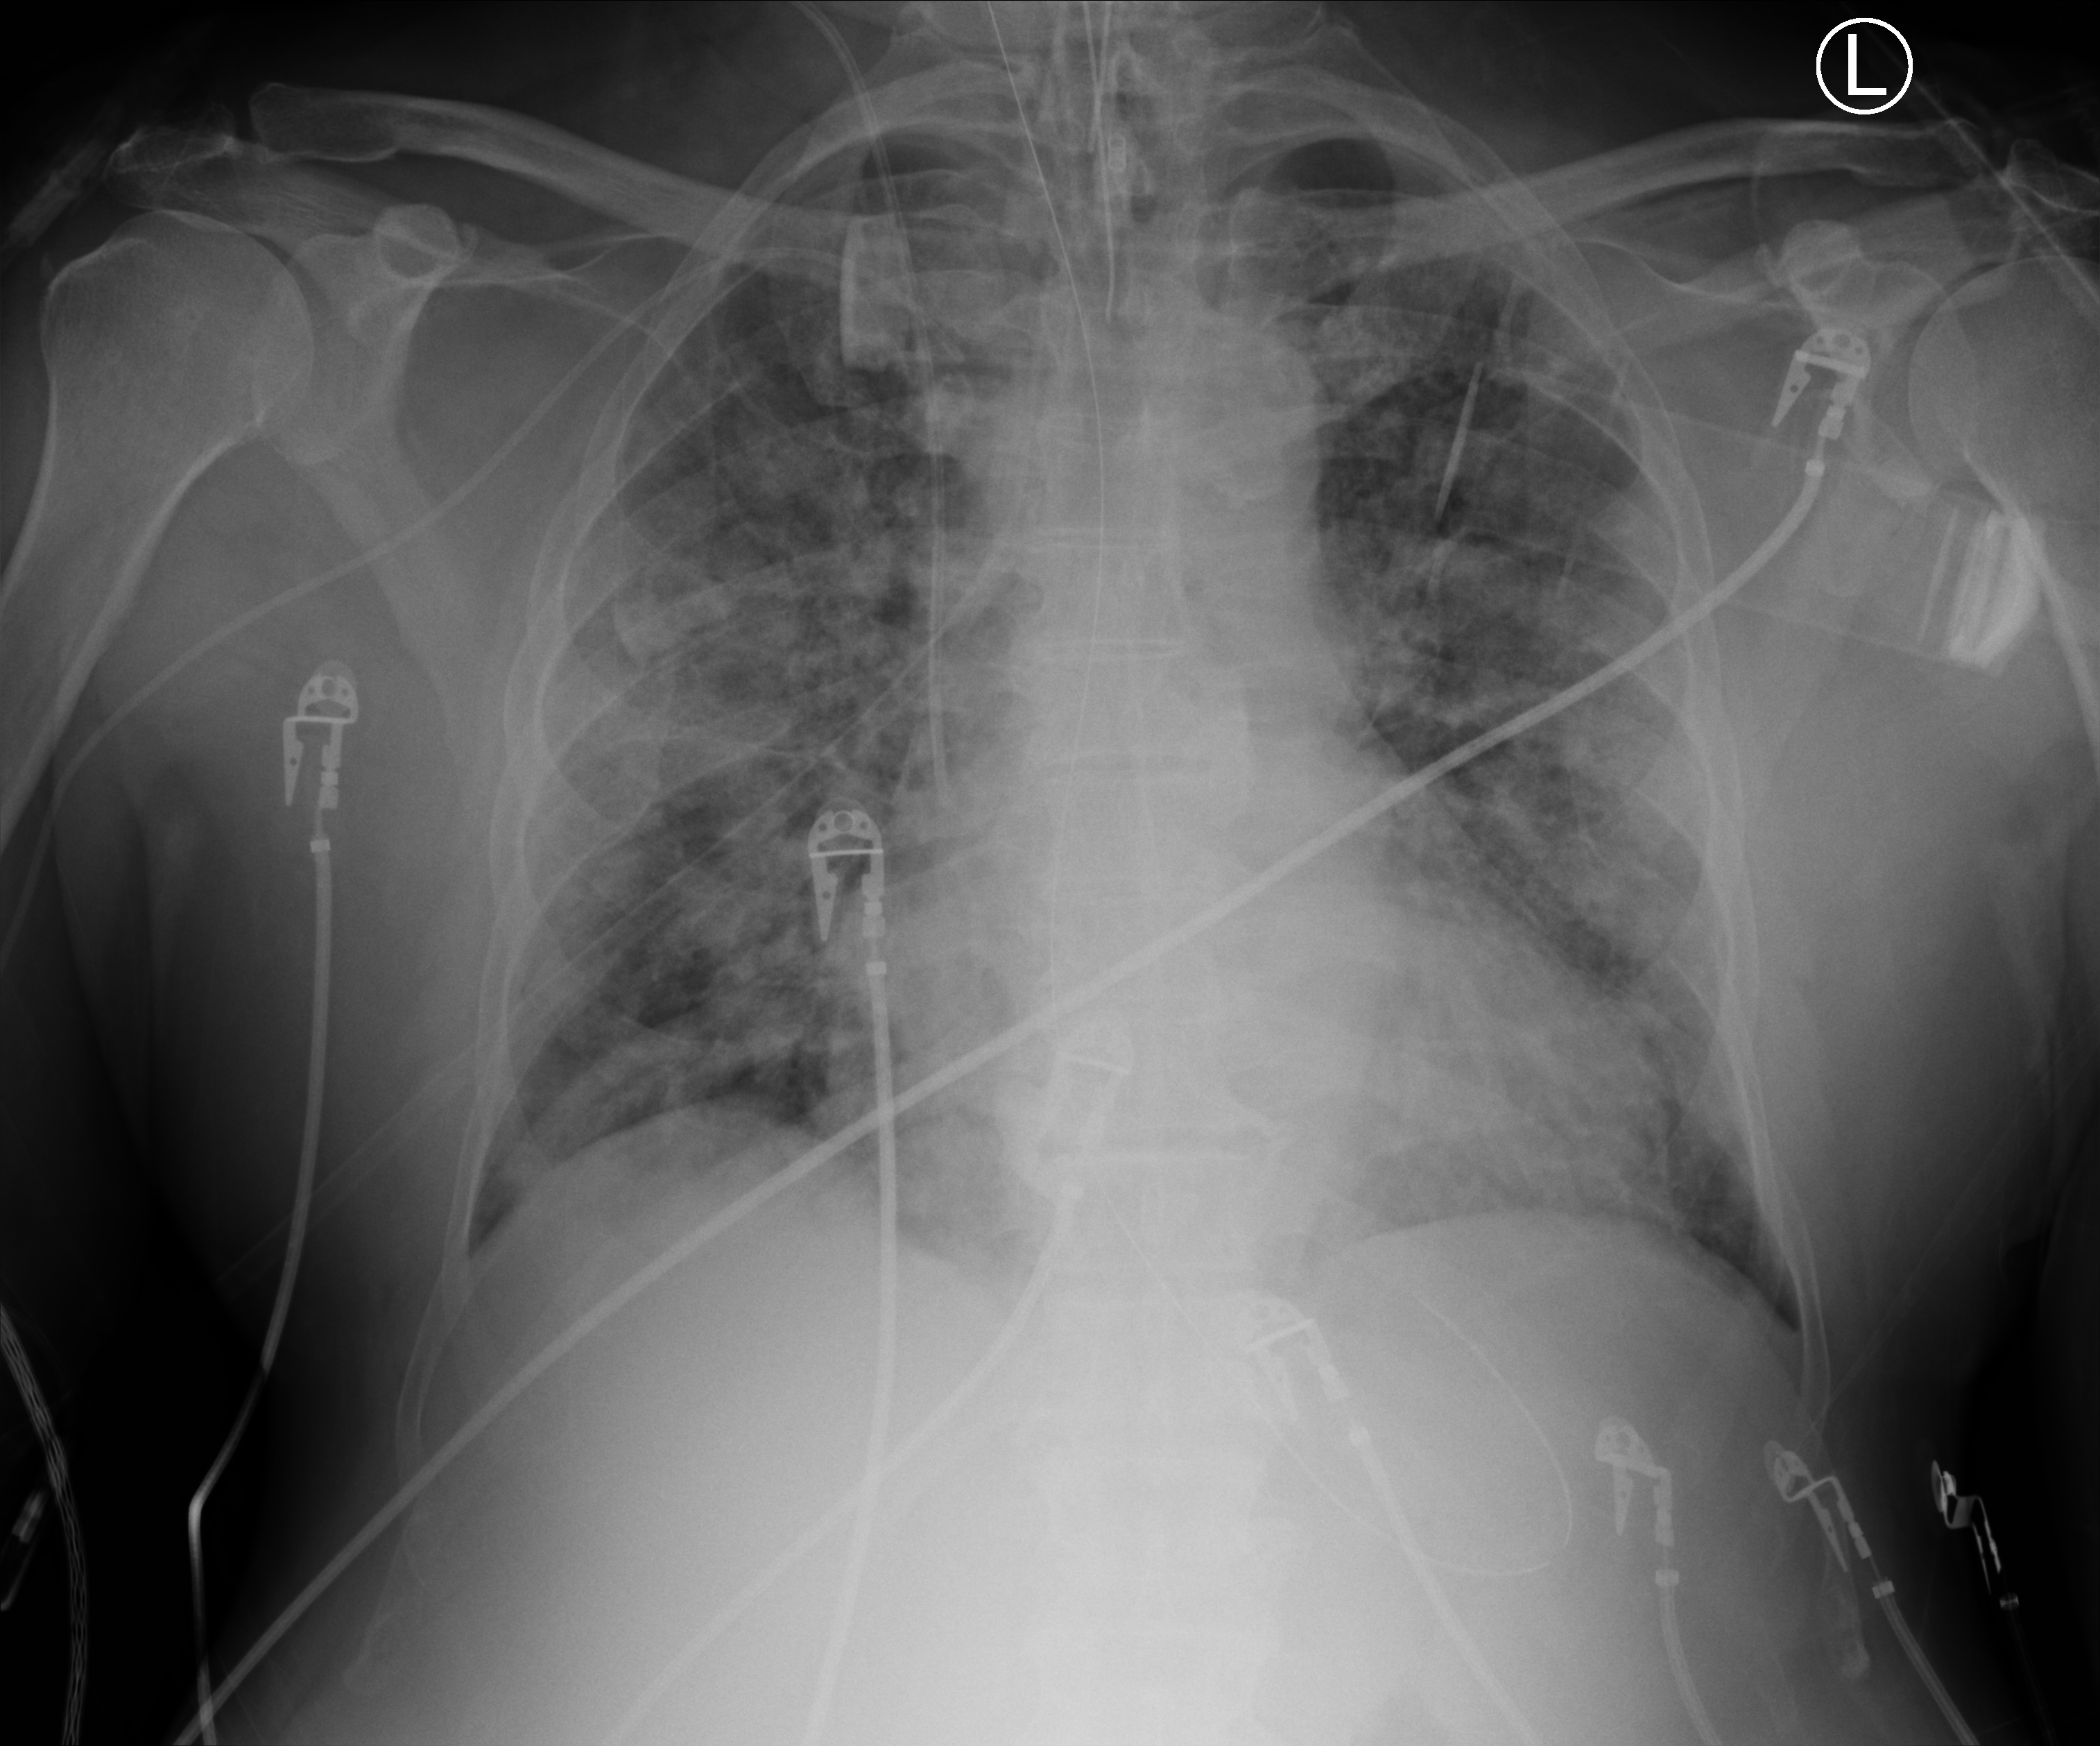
Chest X-ray, frontal view.
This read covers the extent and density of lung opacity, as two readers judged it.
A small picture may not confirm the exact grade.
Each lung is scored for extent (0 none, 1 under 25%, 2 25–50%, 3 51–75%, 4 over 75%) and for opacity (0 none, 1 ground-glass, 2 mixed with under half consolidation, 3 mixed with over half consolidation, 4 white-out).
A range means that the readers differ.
Right lung extent 4, opacity 1–2; left lung extent 4, opacity 1–2. Mean totals: extent 8 of 8, opacity 3 of 8.